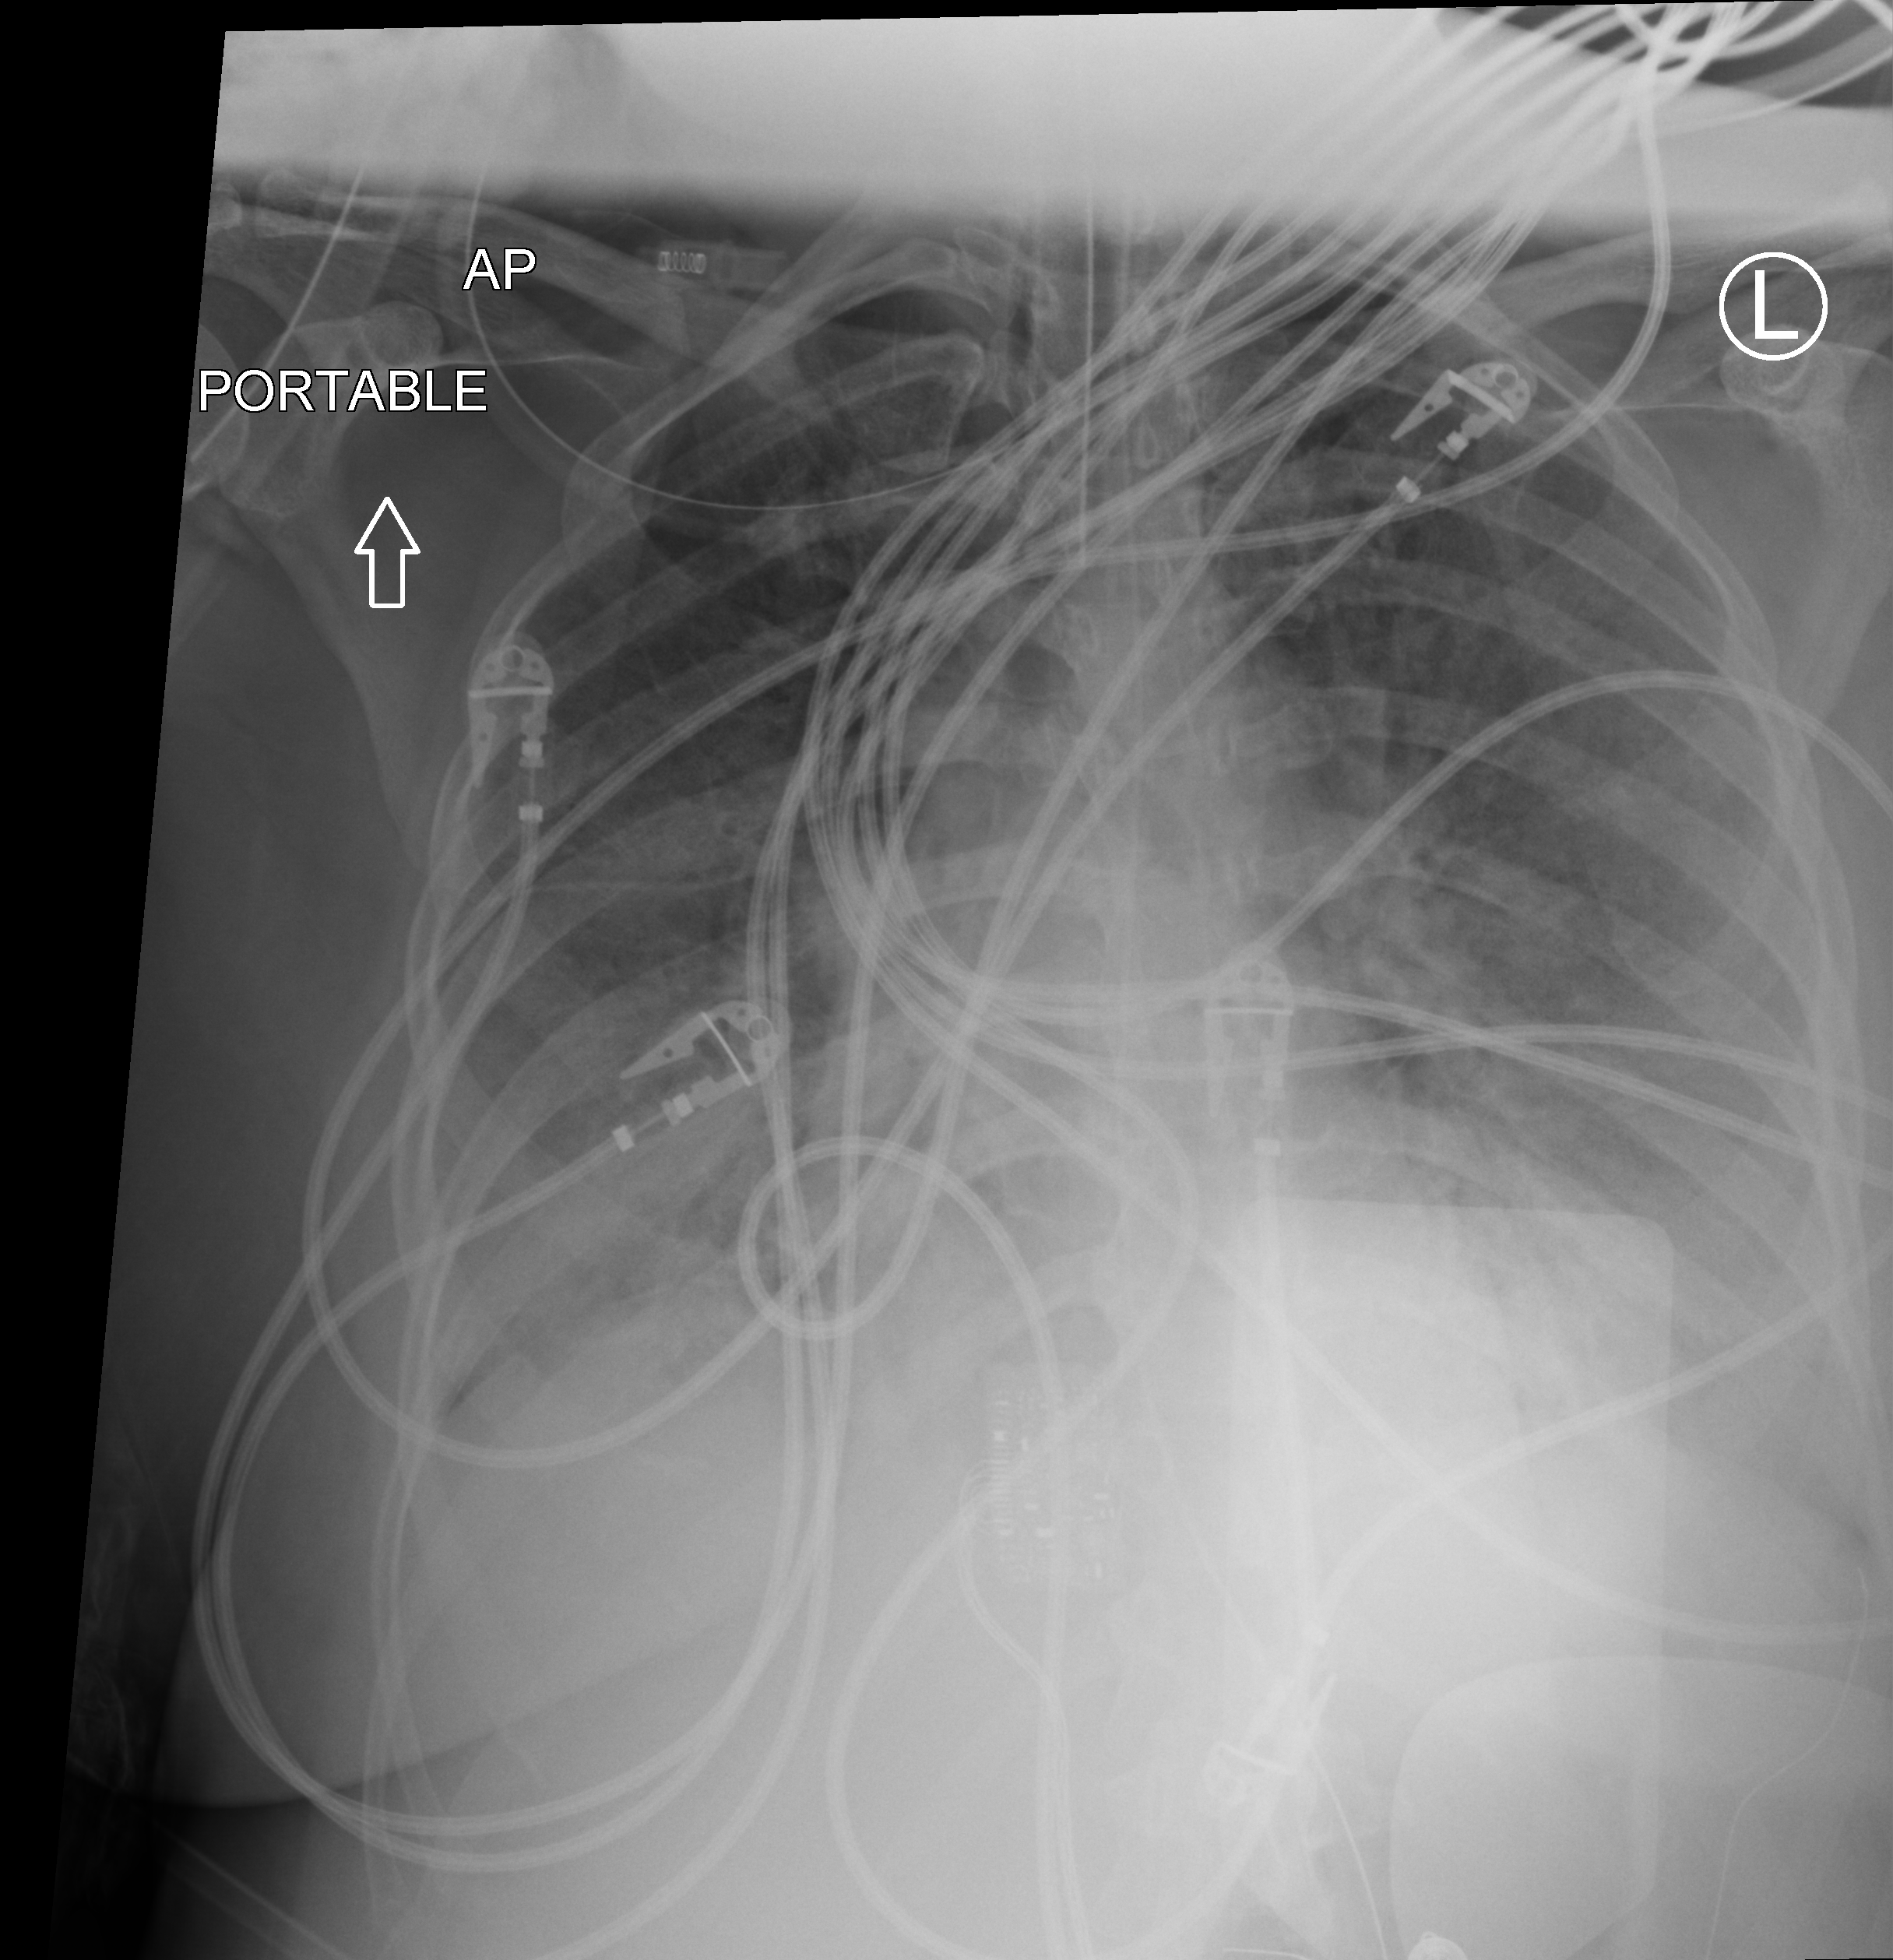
Frontal chest radiograph.
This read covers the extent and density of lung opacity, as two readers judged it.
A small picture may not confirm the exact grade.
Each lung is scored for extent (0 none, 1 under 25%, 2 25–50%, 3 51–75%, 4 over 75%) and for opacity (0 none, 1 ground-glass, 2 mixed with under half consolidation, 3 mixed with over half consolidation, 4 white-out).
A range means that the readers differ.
Right lung extent 4, opacity 3; left lung extent 4, opacity 3. Mean totals: extent 8 of 8, opacity 6 of 8.